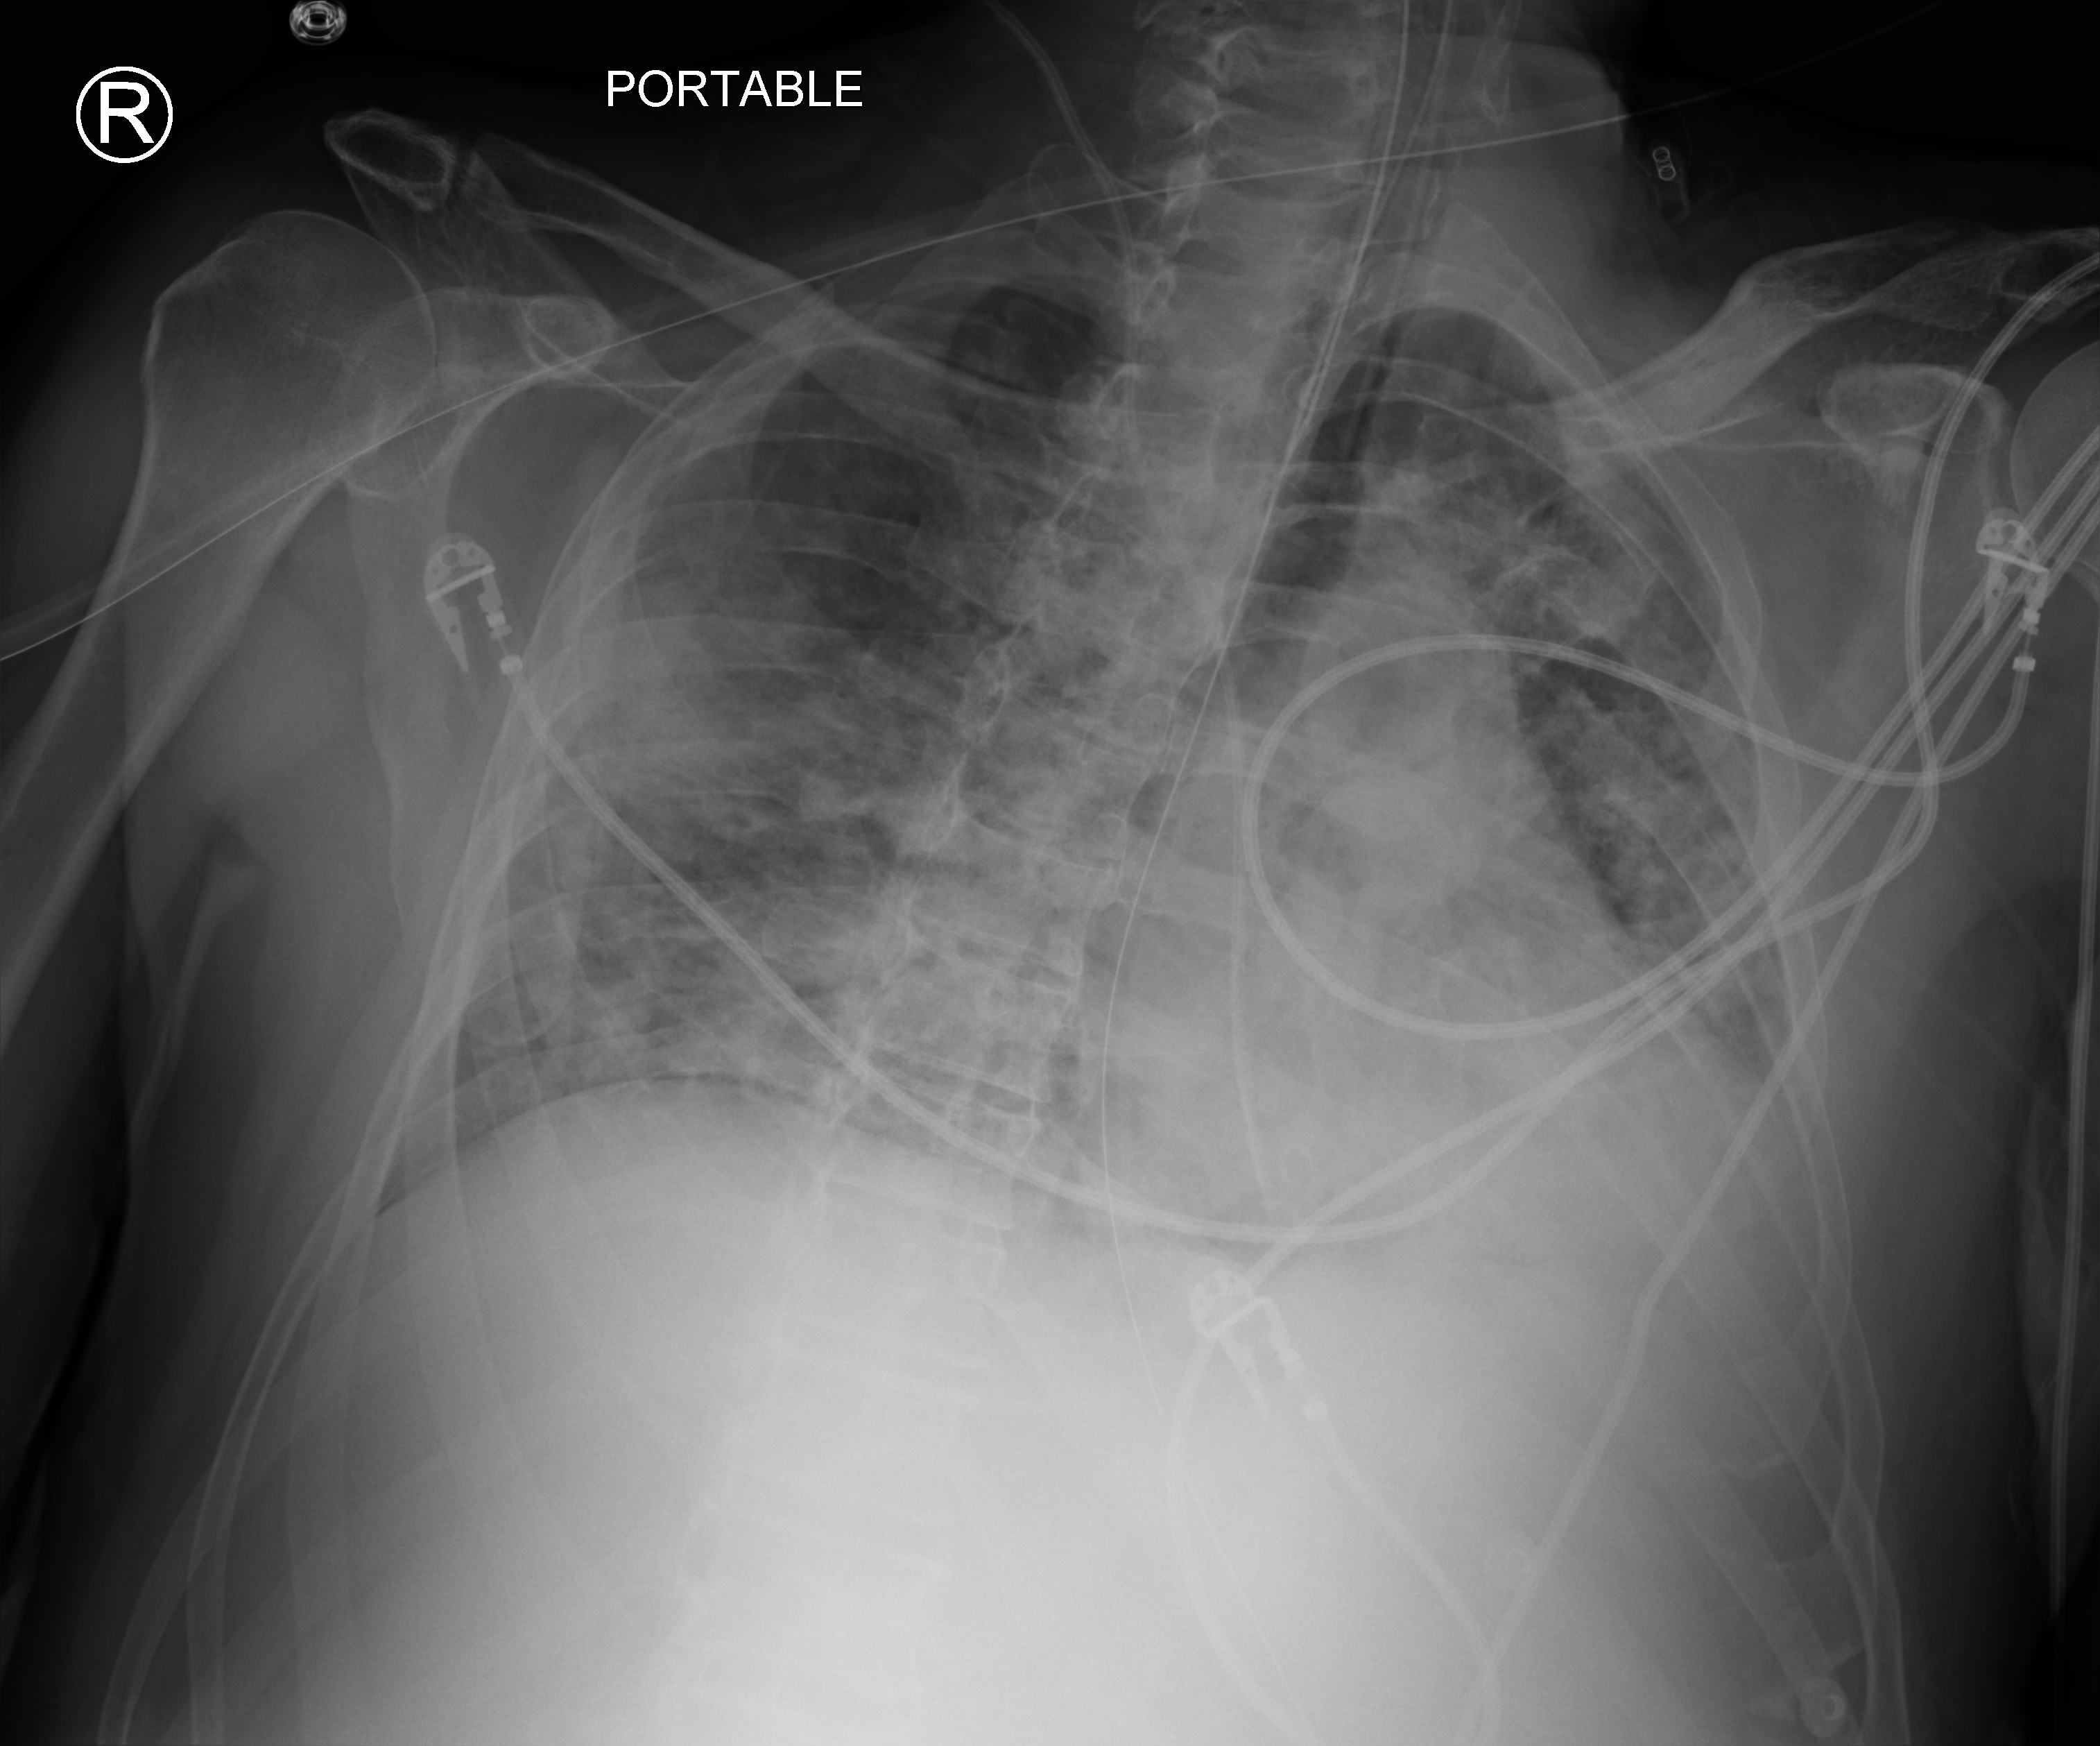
Frontal chest film.
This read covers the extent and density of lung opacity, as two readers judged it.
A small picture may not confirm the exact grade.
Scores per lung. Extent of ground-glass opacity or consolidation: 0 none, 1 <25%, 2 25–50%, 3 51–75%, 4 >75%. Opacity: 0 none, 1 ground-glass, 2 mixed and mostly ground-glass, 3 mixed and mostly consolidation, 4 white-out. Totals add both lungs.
{"reads": [{"right_extent": 4, "right_opacity": 2, "left_extent": 4, "left_opacity": 3}, {"right_extent": 4, "right_opacity": 3, "left_extent": 4, "left_opacity": 3}]}